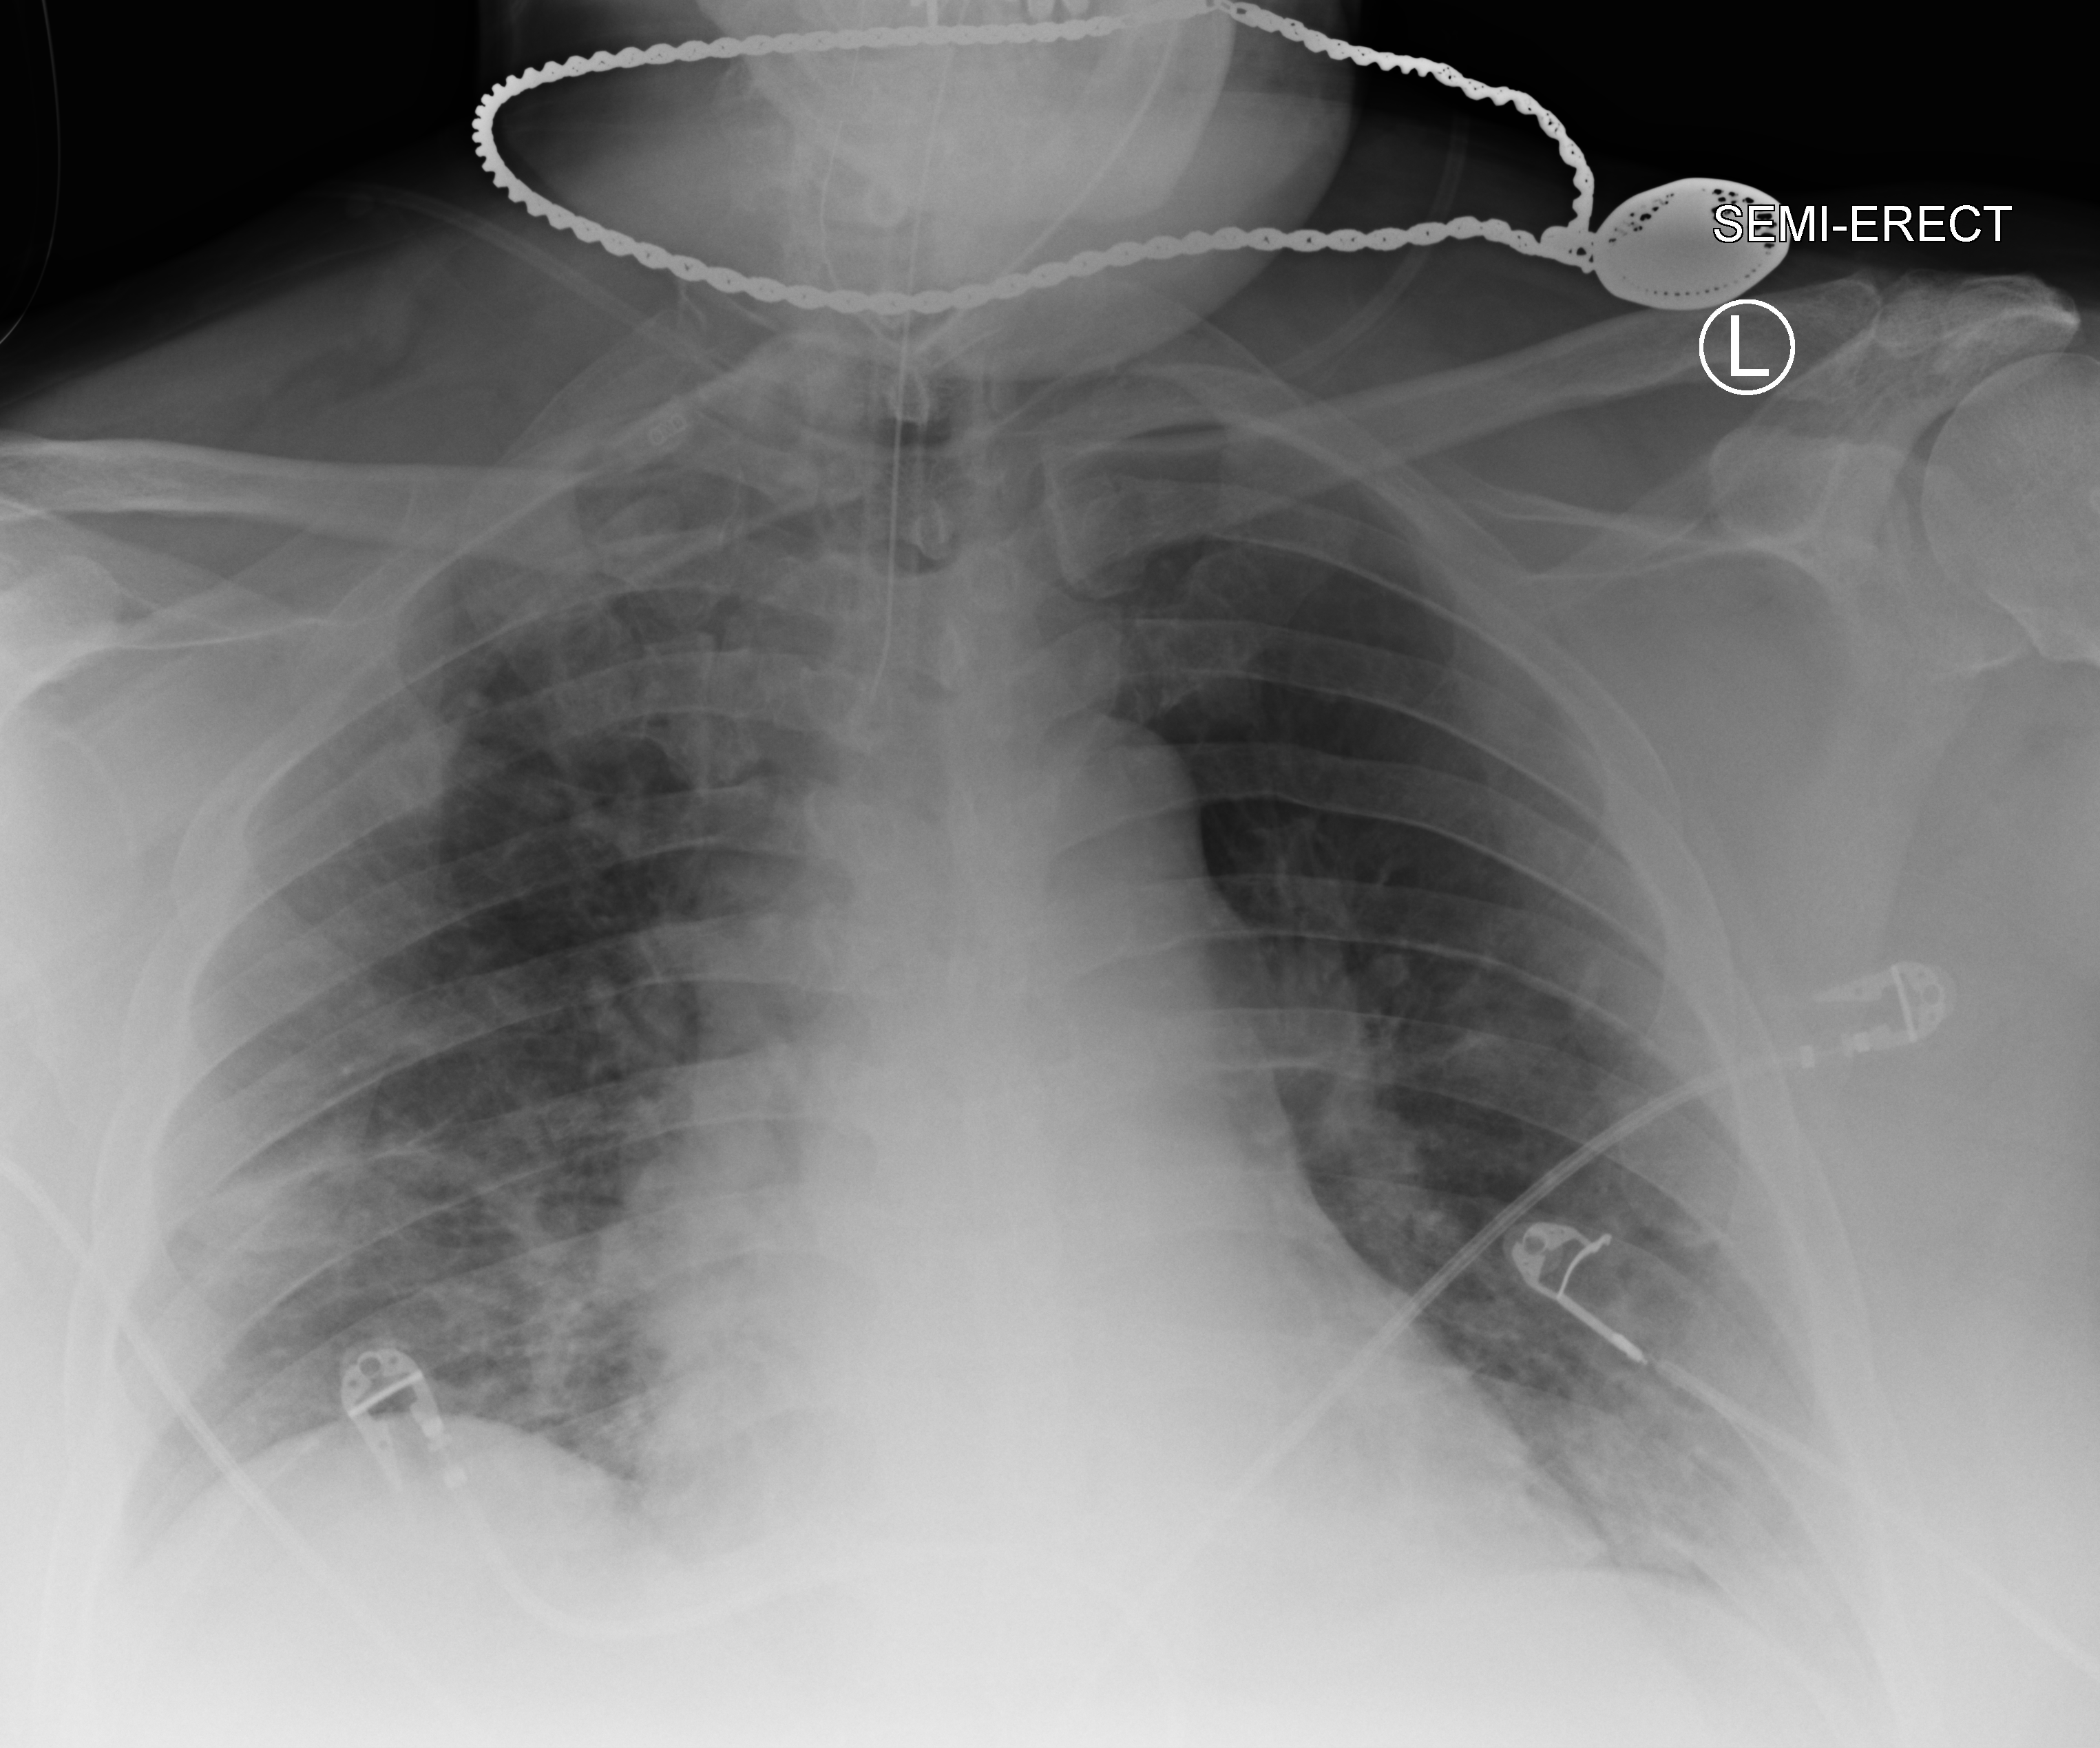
Frontal chest radiograph.
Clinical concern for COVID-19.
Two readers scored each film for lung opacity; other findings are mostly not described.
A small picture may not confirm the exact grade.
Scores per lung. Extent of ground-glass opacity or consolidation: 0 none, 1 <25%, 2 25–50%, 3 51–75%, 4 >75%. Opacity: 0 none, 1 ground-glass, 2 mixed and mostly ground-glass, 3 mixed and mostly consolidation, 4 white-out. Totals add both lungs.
Reader 1: extent right 2, left 1 (total 3); opacity right 1, left 1 (total 2).
Reader 2: extent right 3, left 2 (total 5); opacity right 1, left 1 (total 2).